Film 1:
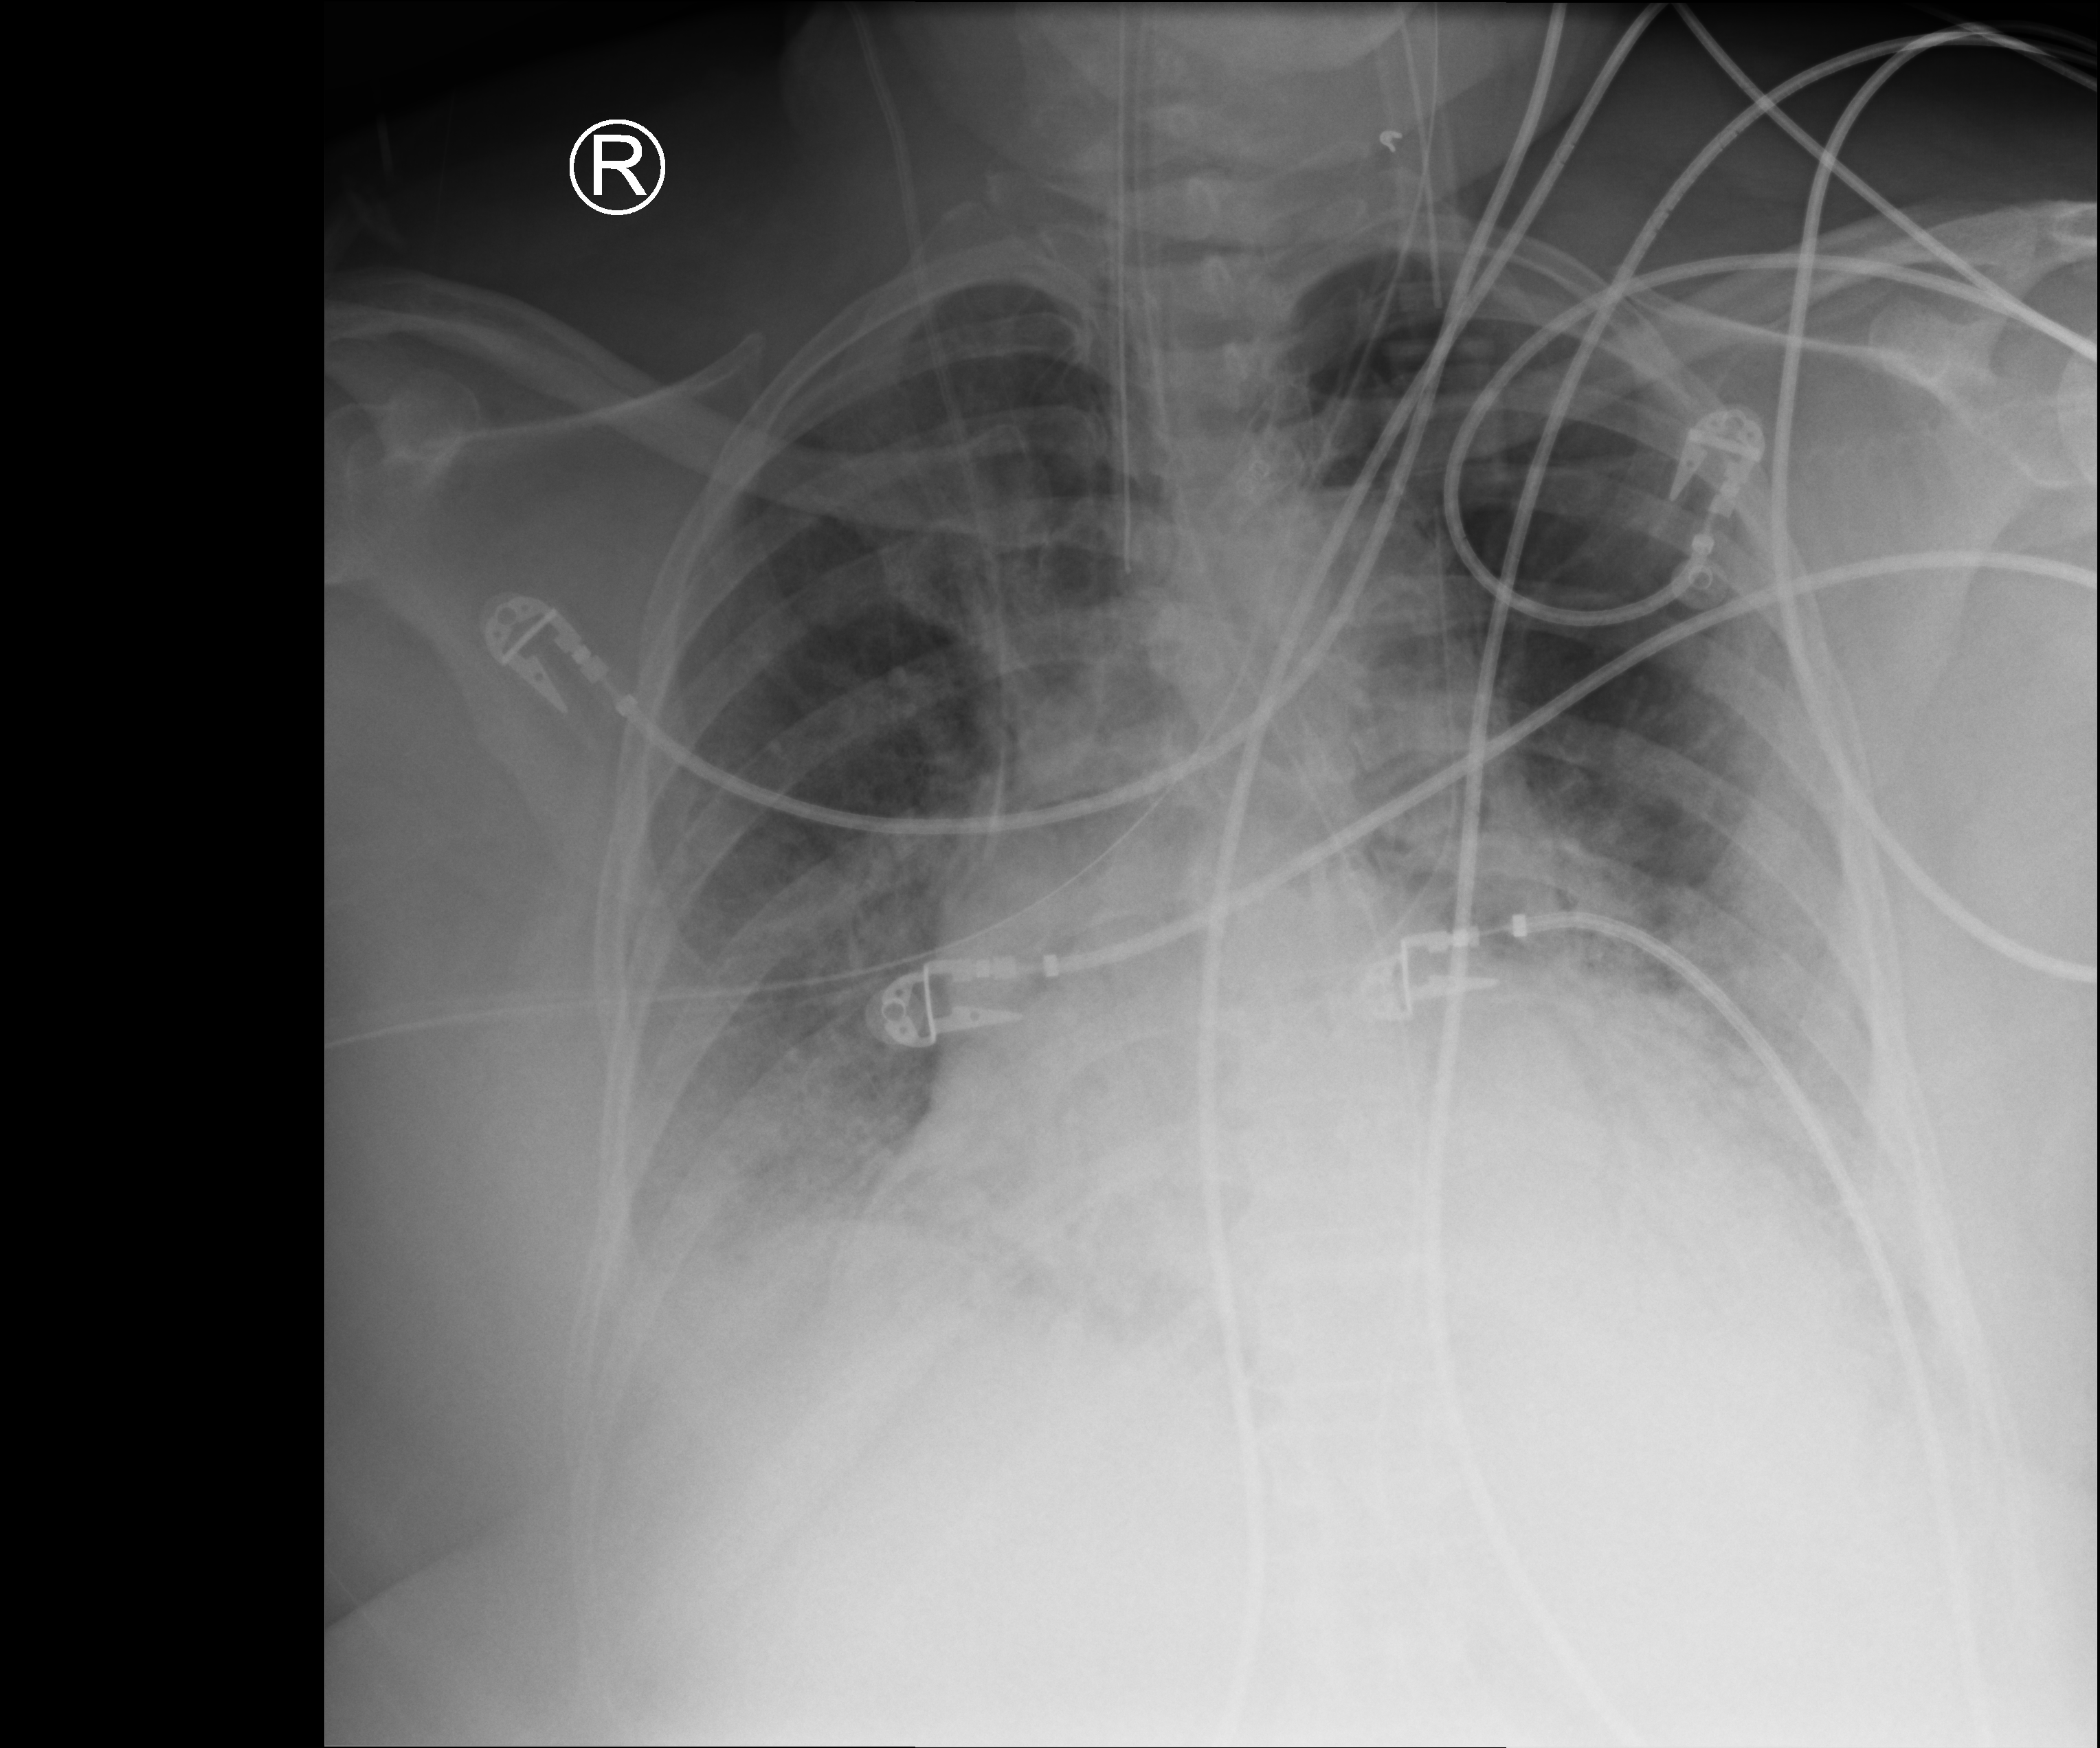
Chest X-ray, frontal view.
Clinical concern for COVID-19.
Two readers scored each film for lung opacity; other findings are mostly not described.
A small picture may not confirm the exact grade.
Right lung: ground-glass opacity, involving 25–75% (readers differ). Left lung: mixed opacity, mostly ground-glass, involving 25–50%.
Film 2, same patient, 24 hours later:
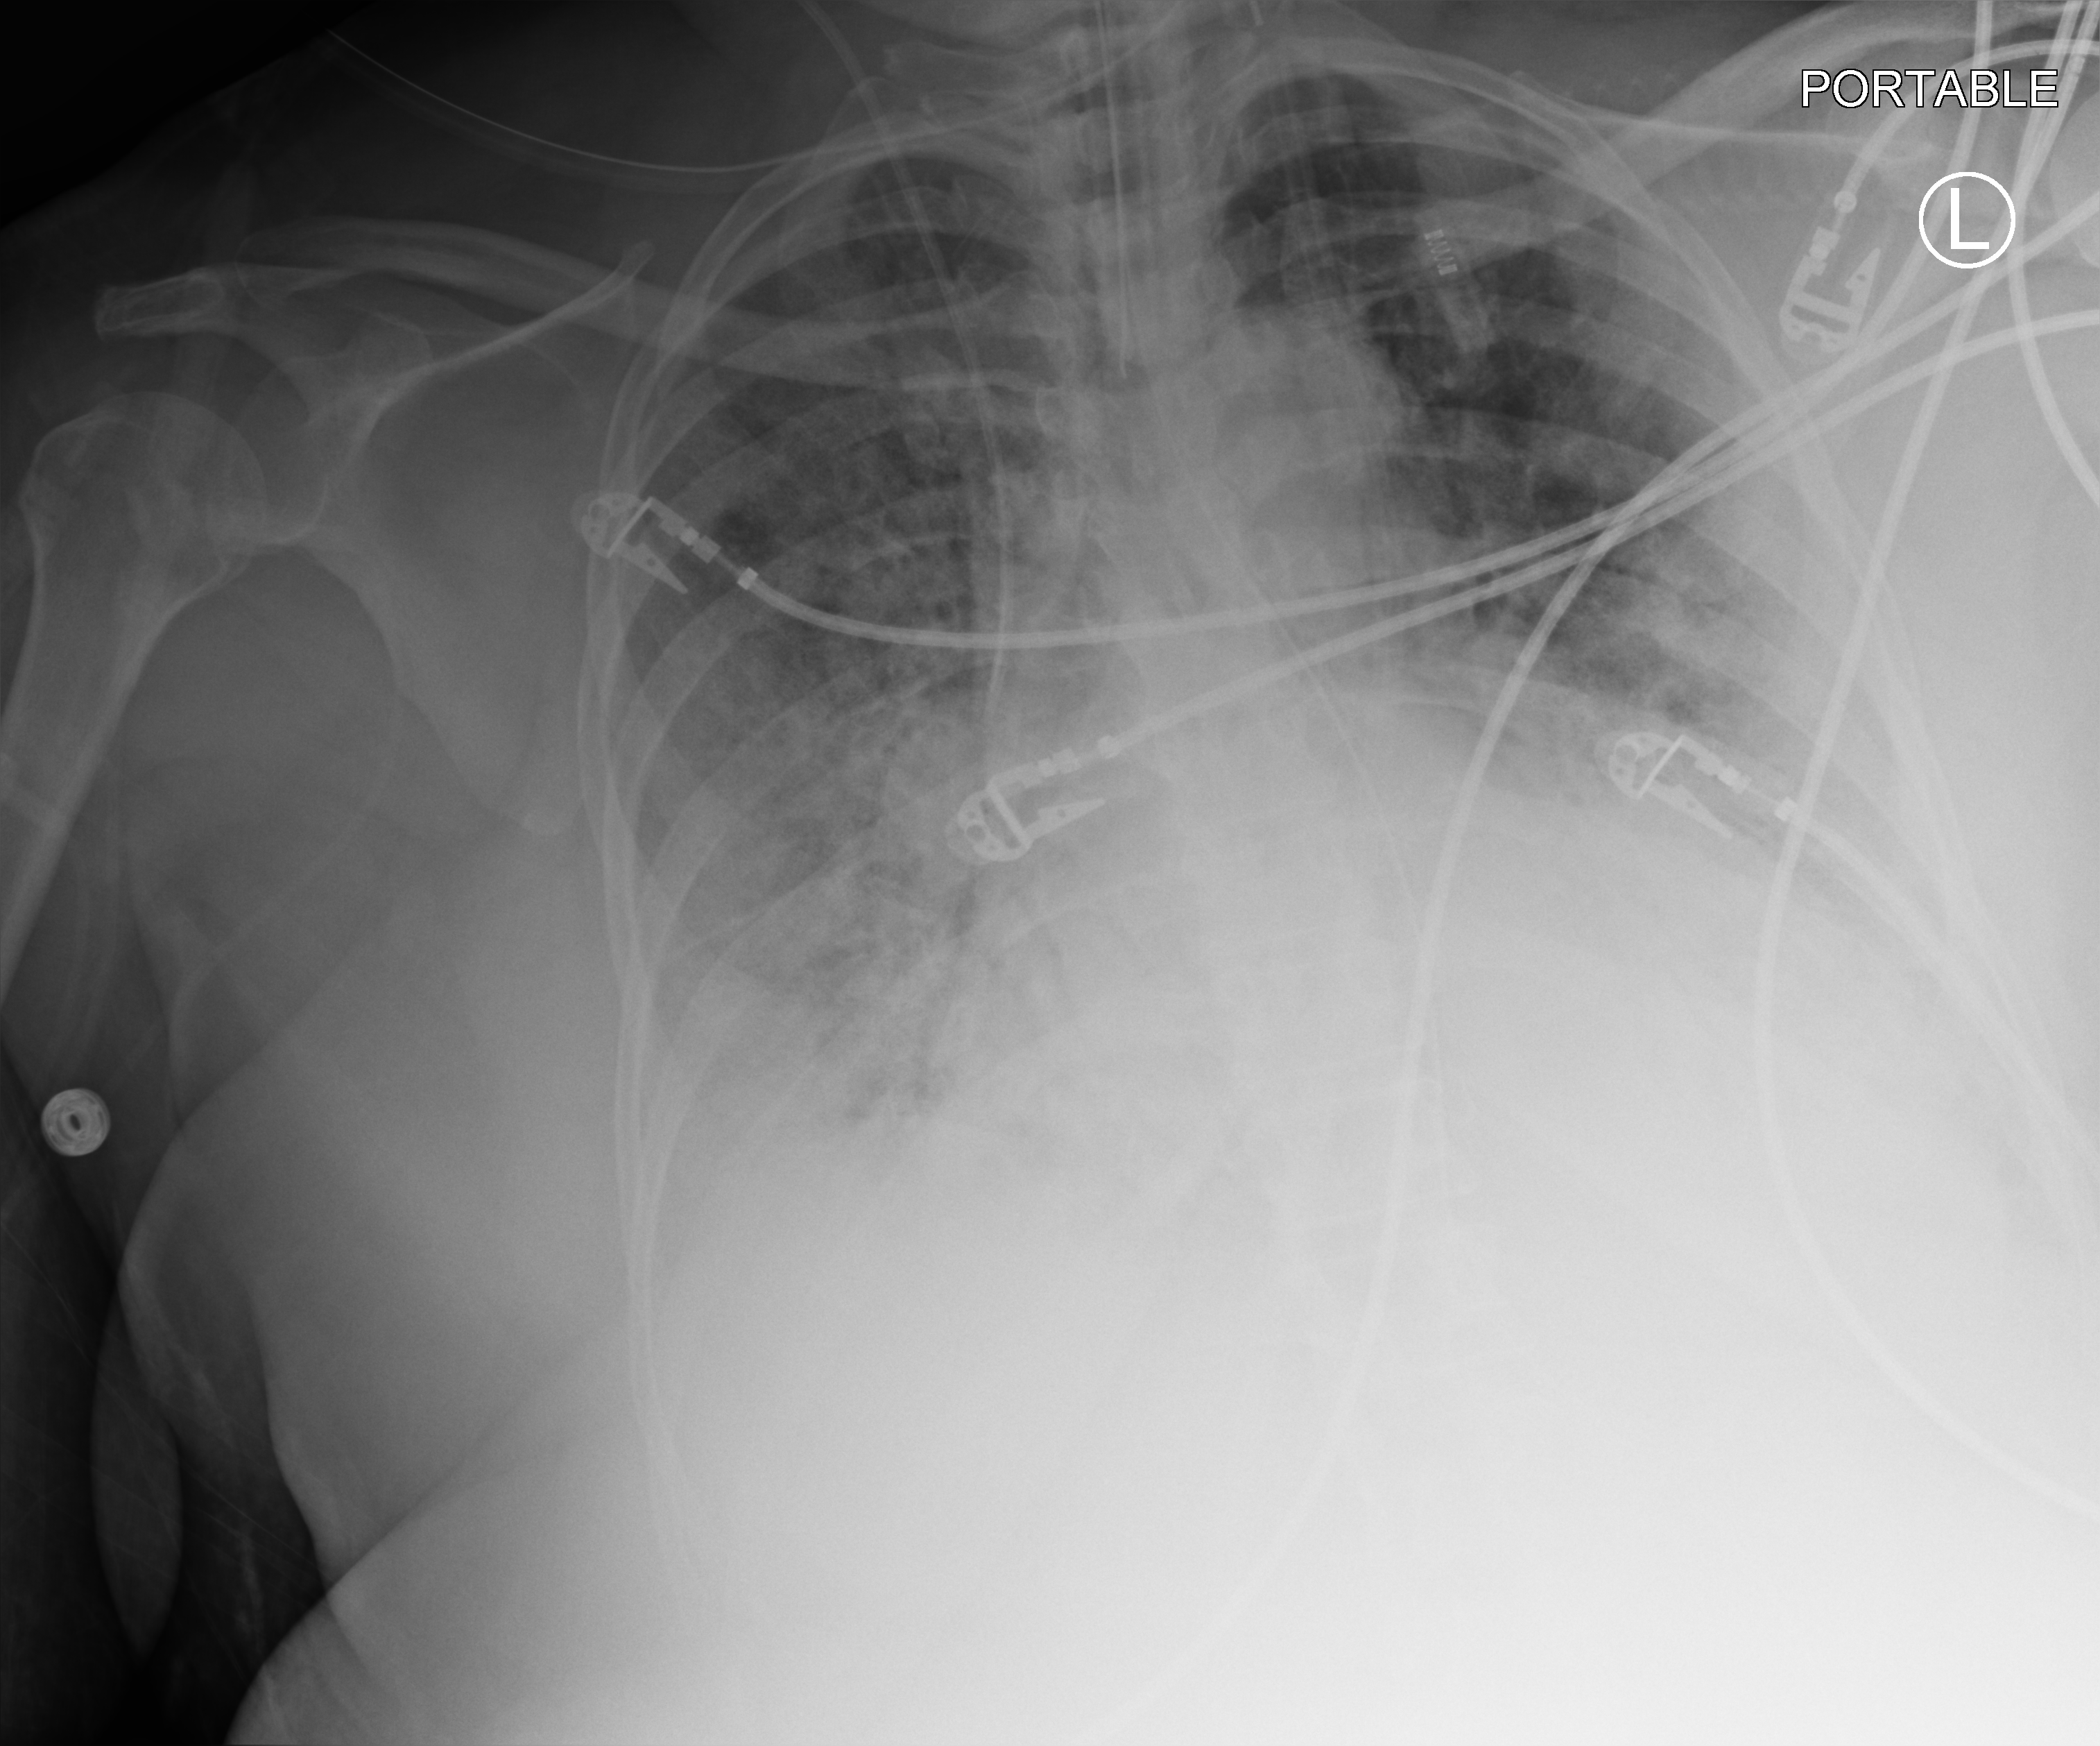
Right lung: mixed opacity, mostly consolidation, involving over 75%. Left lung: mixed opacity, mostly ground-glass, involving 25–75% (readers differ).
Mean total extent rose from 4.5 of 8 on the first film to 6.5 on the last.